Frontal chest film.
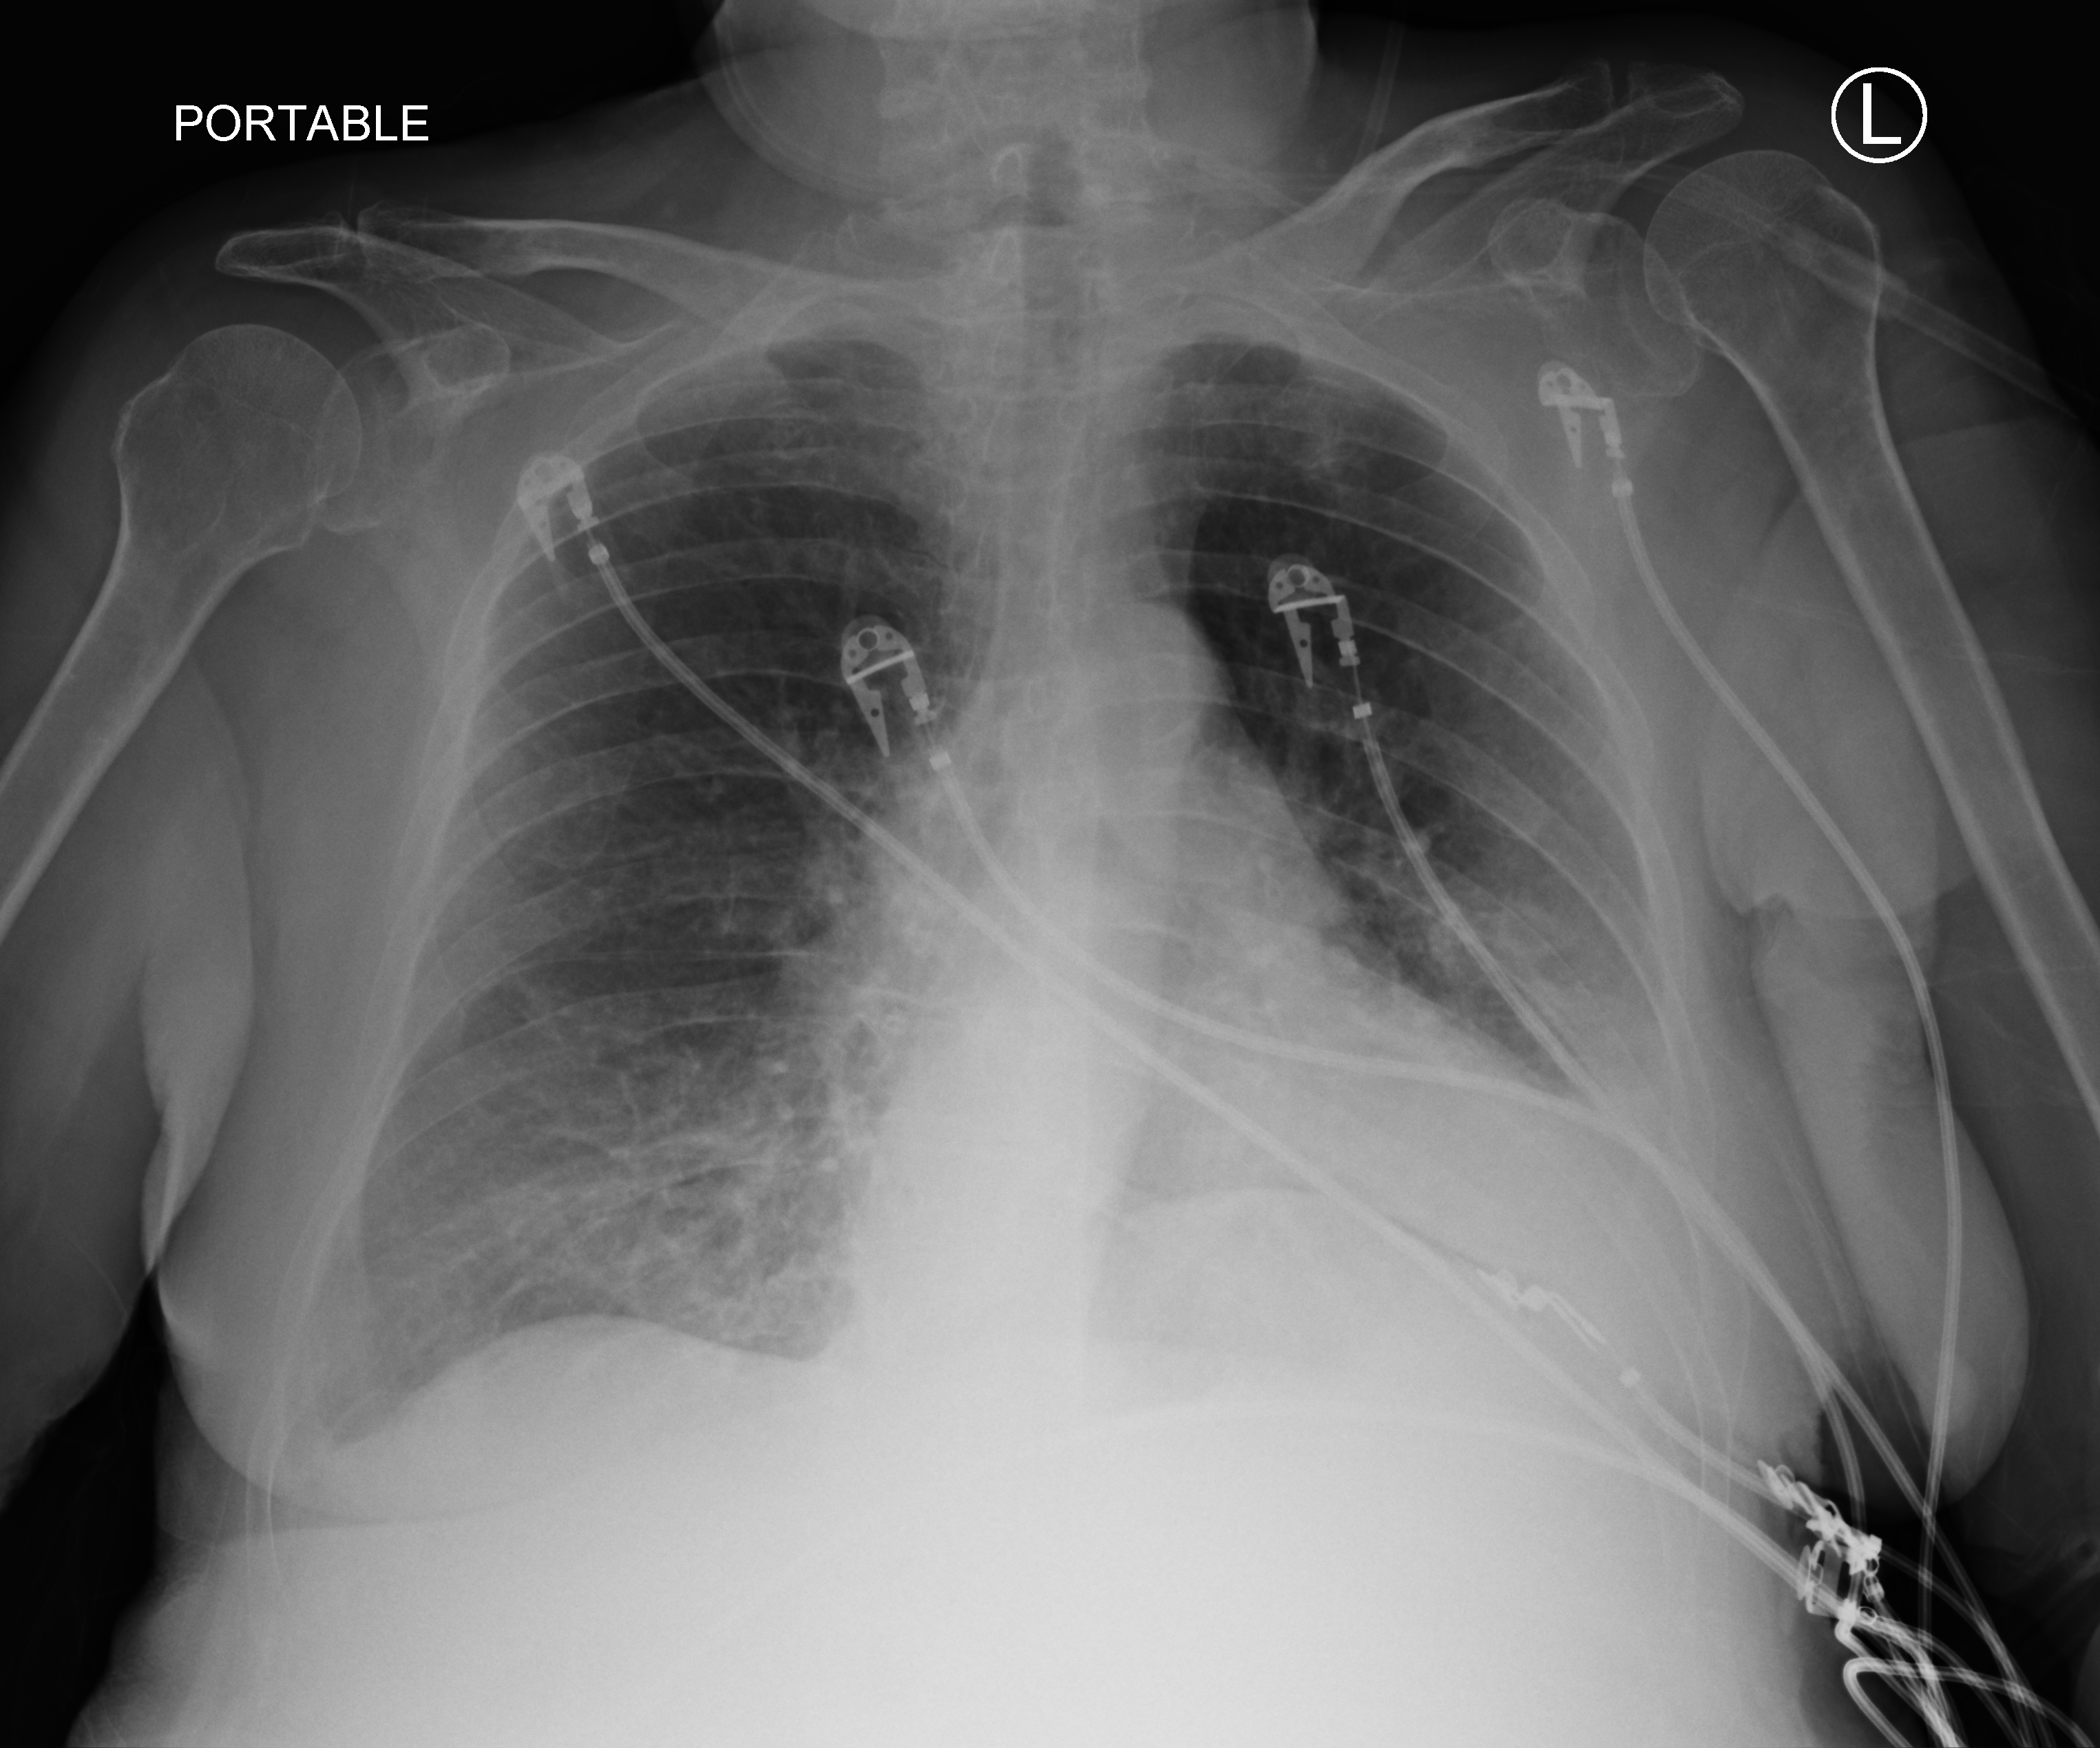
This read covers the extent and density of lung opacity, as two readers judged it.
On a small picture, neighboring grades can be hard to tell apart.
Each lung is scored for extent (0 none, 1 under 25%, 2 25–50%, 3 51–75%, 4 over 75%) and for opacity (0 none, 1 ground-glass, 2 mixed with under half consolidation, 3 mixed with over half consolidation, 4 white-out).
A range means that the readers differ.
Right lung extent 1–2, opacity 1; left lung extent 2, opacity 1–3. Mean totals: extent 3.5 of 8, opacity 3 of 8.